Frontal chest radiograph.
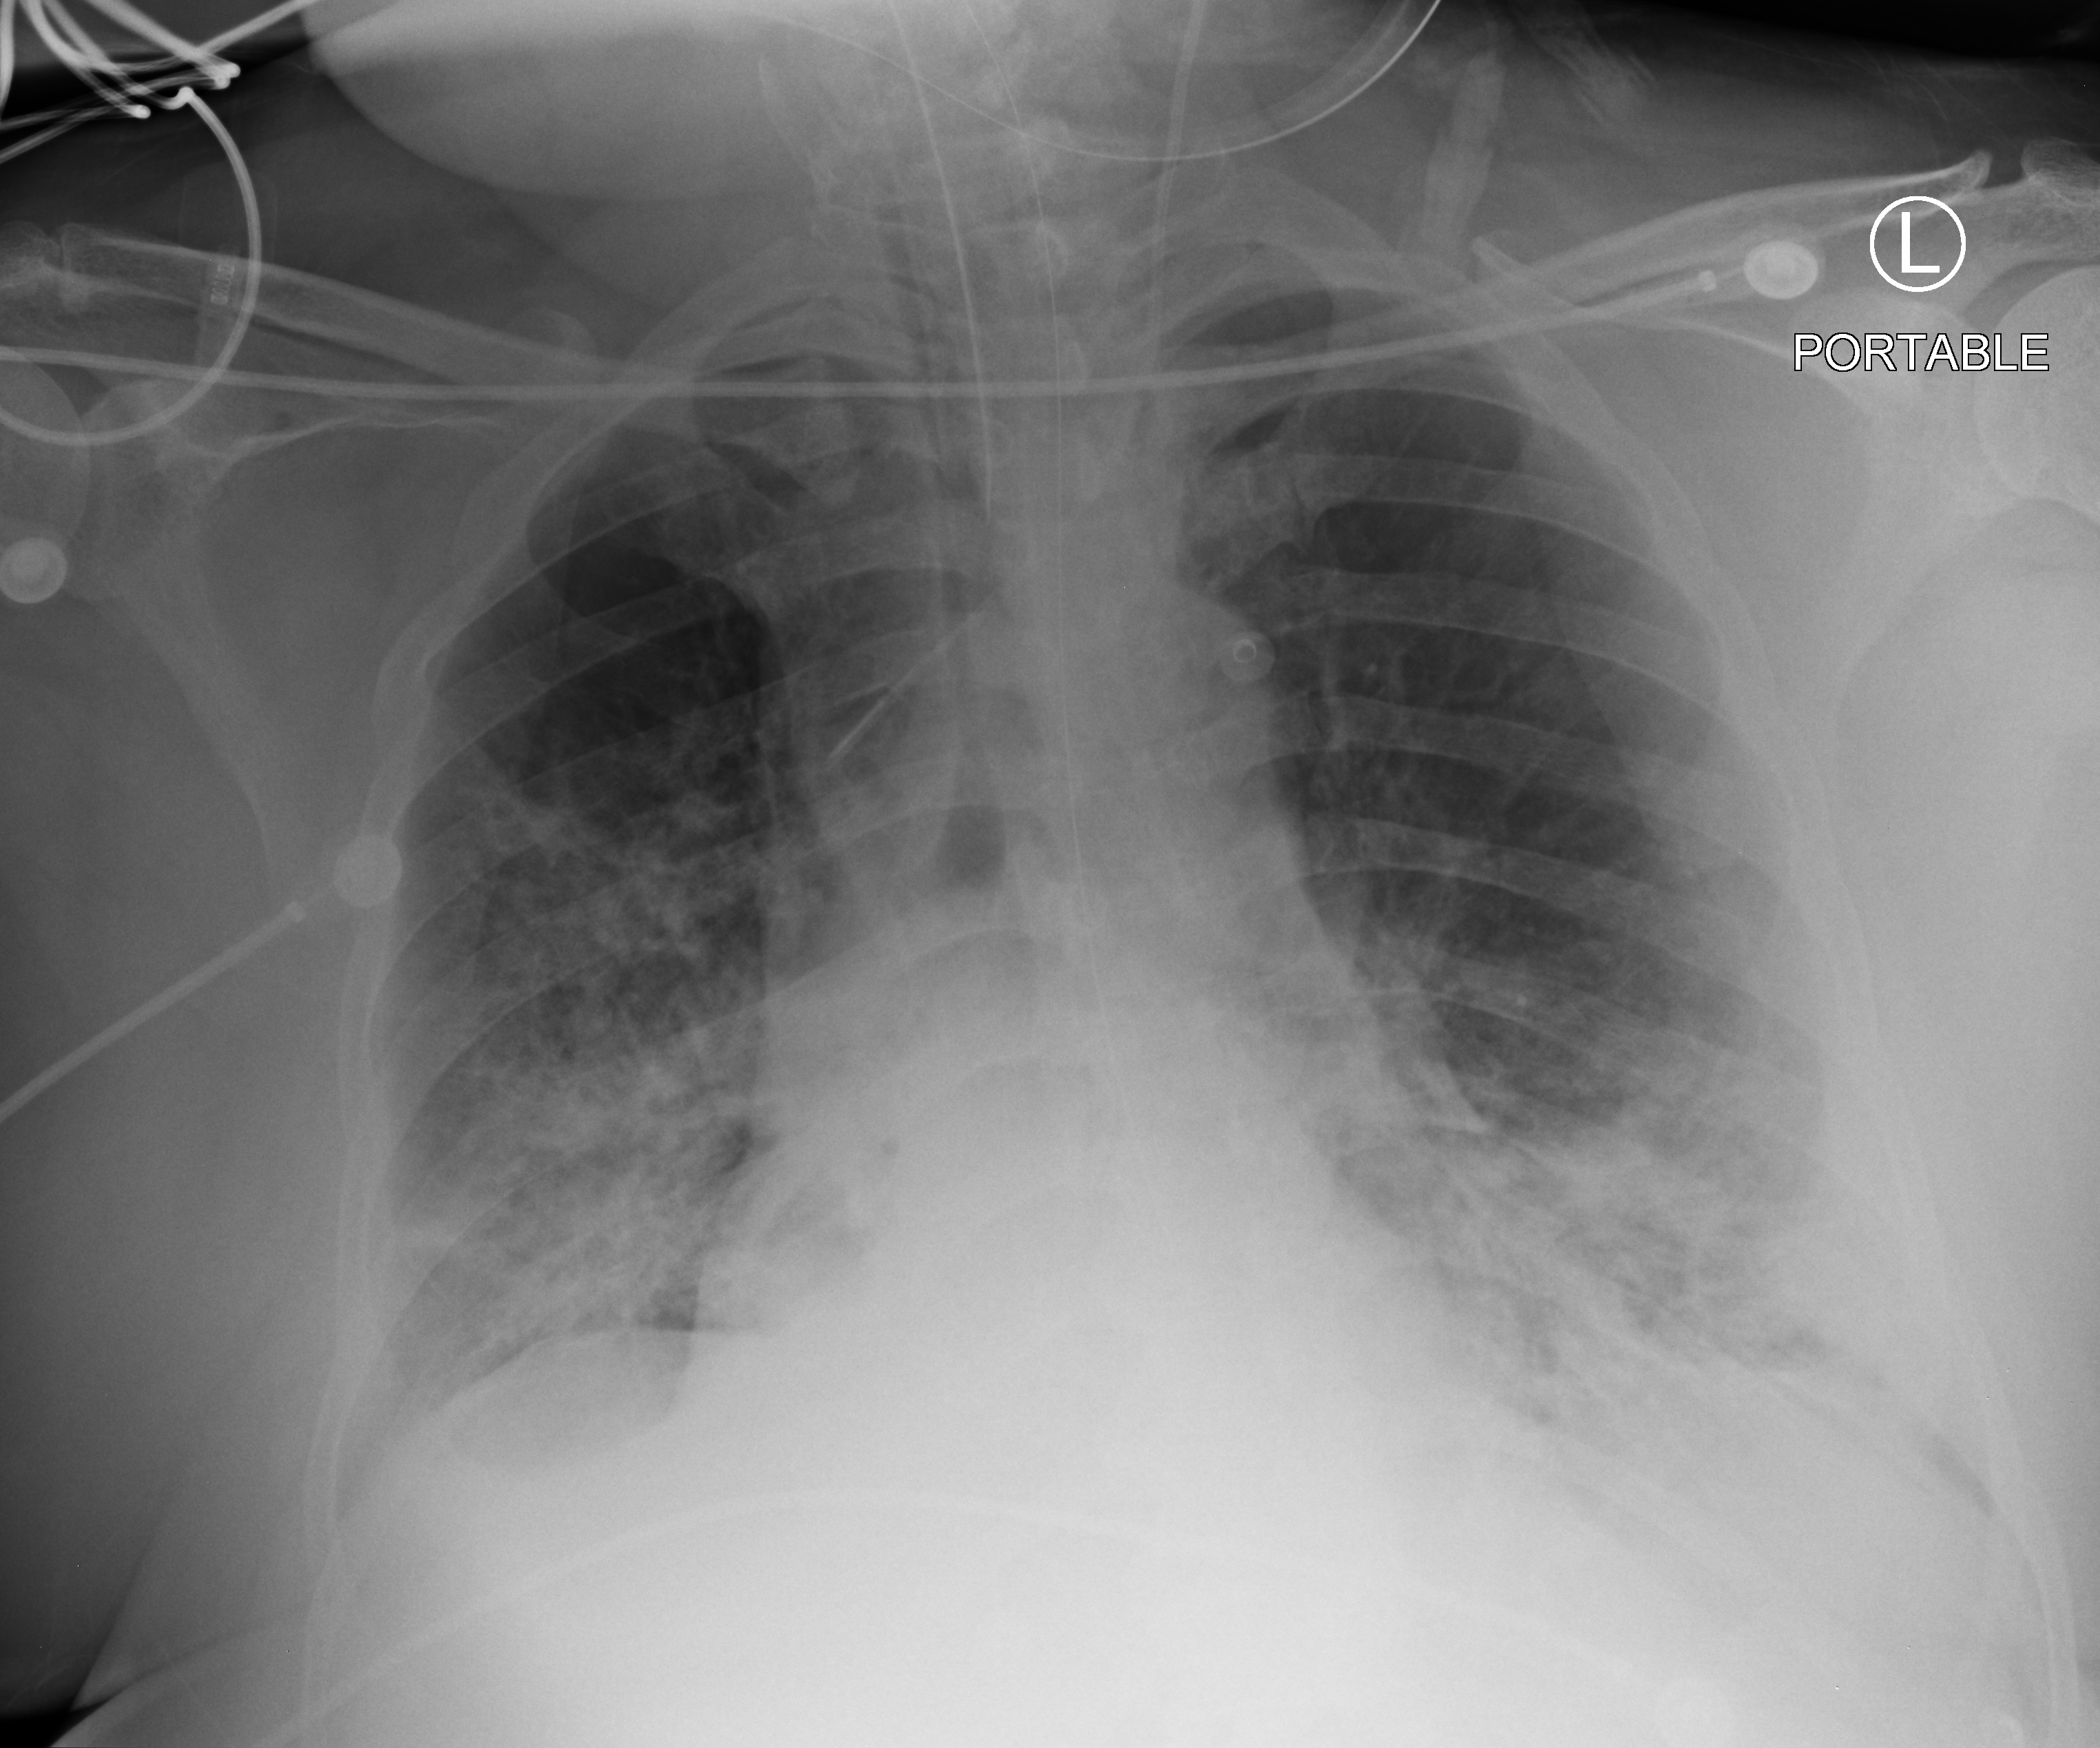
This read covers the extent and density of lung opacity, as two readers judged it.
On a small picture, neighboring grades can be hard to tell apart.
Right lung: mixed opacity, mostly ground-glass, involving 51–75%. Left lung: mixed opacity, mostly consolidation, involving 25–75% (readers differ).